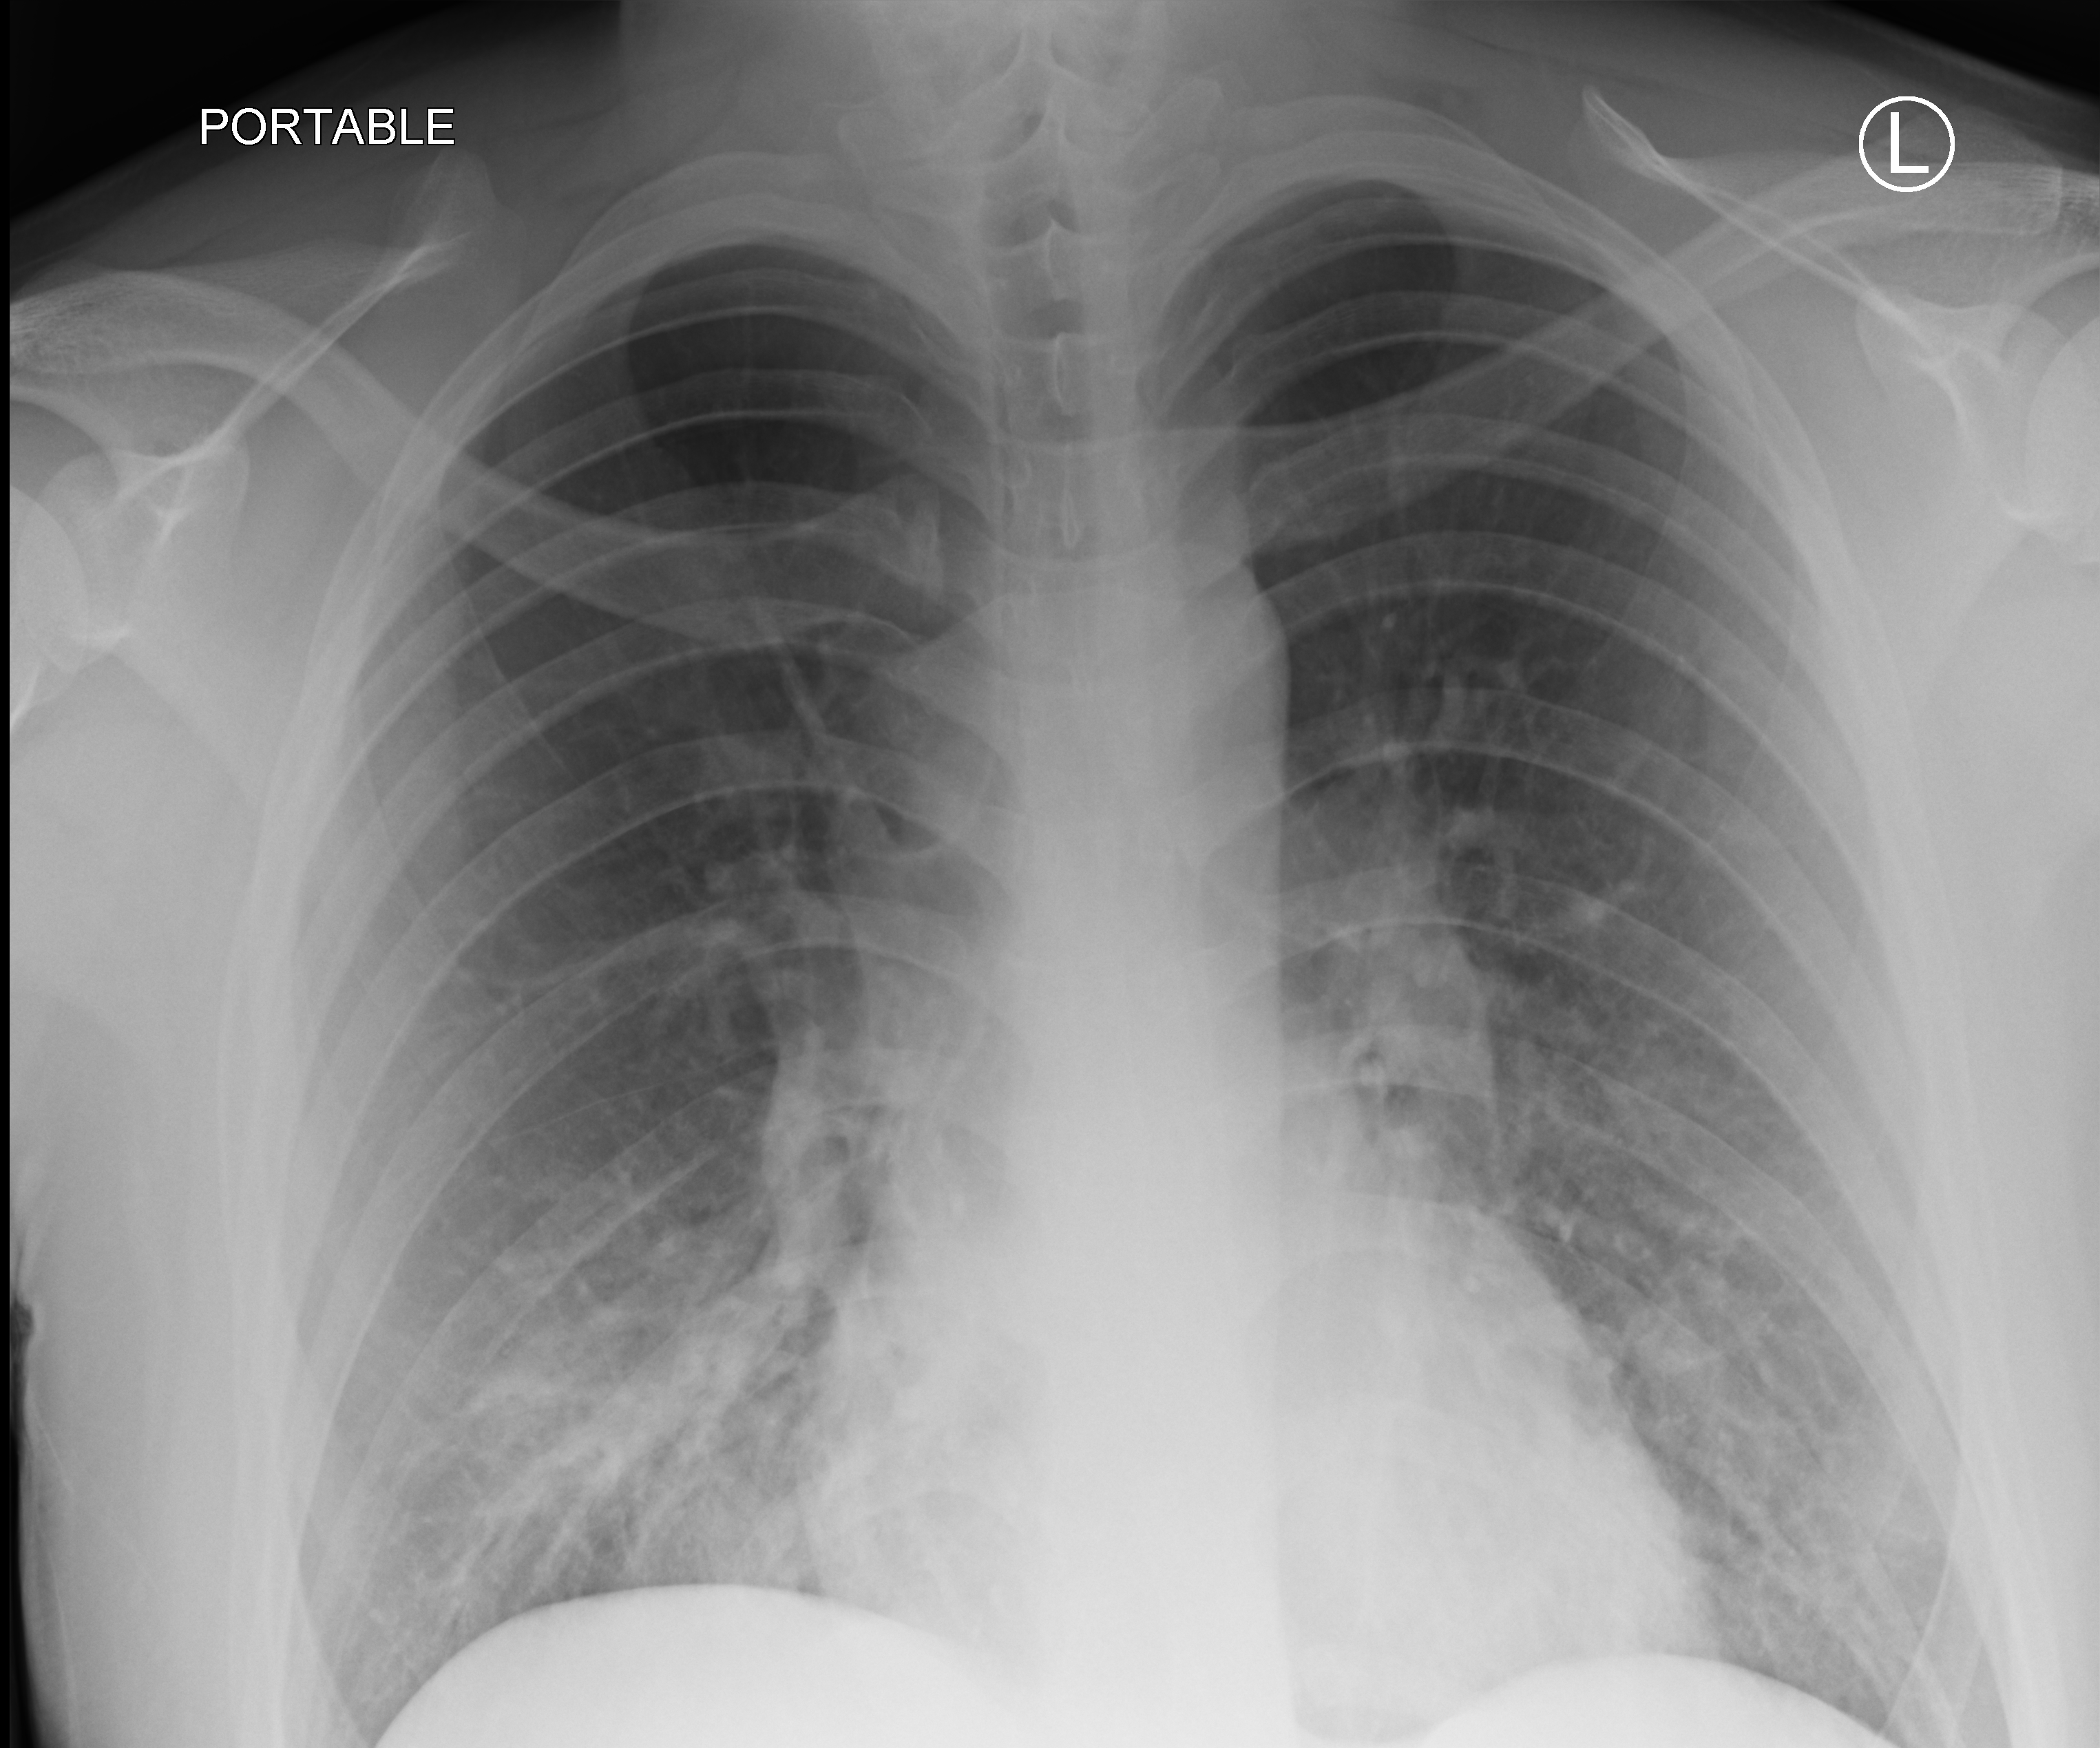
Chest X-ray, frontal view.
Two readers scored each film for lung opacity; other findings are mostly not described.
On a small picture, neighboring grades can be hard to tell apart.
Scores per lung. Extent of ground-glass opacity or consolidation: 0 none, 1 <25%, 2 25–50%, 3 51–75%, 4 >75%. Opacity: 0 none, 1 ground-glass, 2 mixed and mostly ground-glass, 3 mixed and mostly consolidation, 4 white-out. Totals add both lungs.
Reader 1: extent right 2, left 2 (total 4); opacity right 2, left 2 (total 4).
Reader 2: extent right 2, left 2 (total 4); opacity right 2, left 2 (total 4).